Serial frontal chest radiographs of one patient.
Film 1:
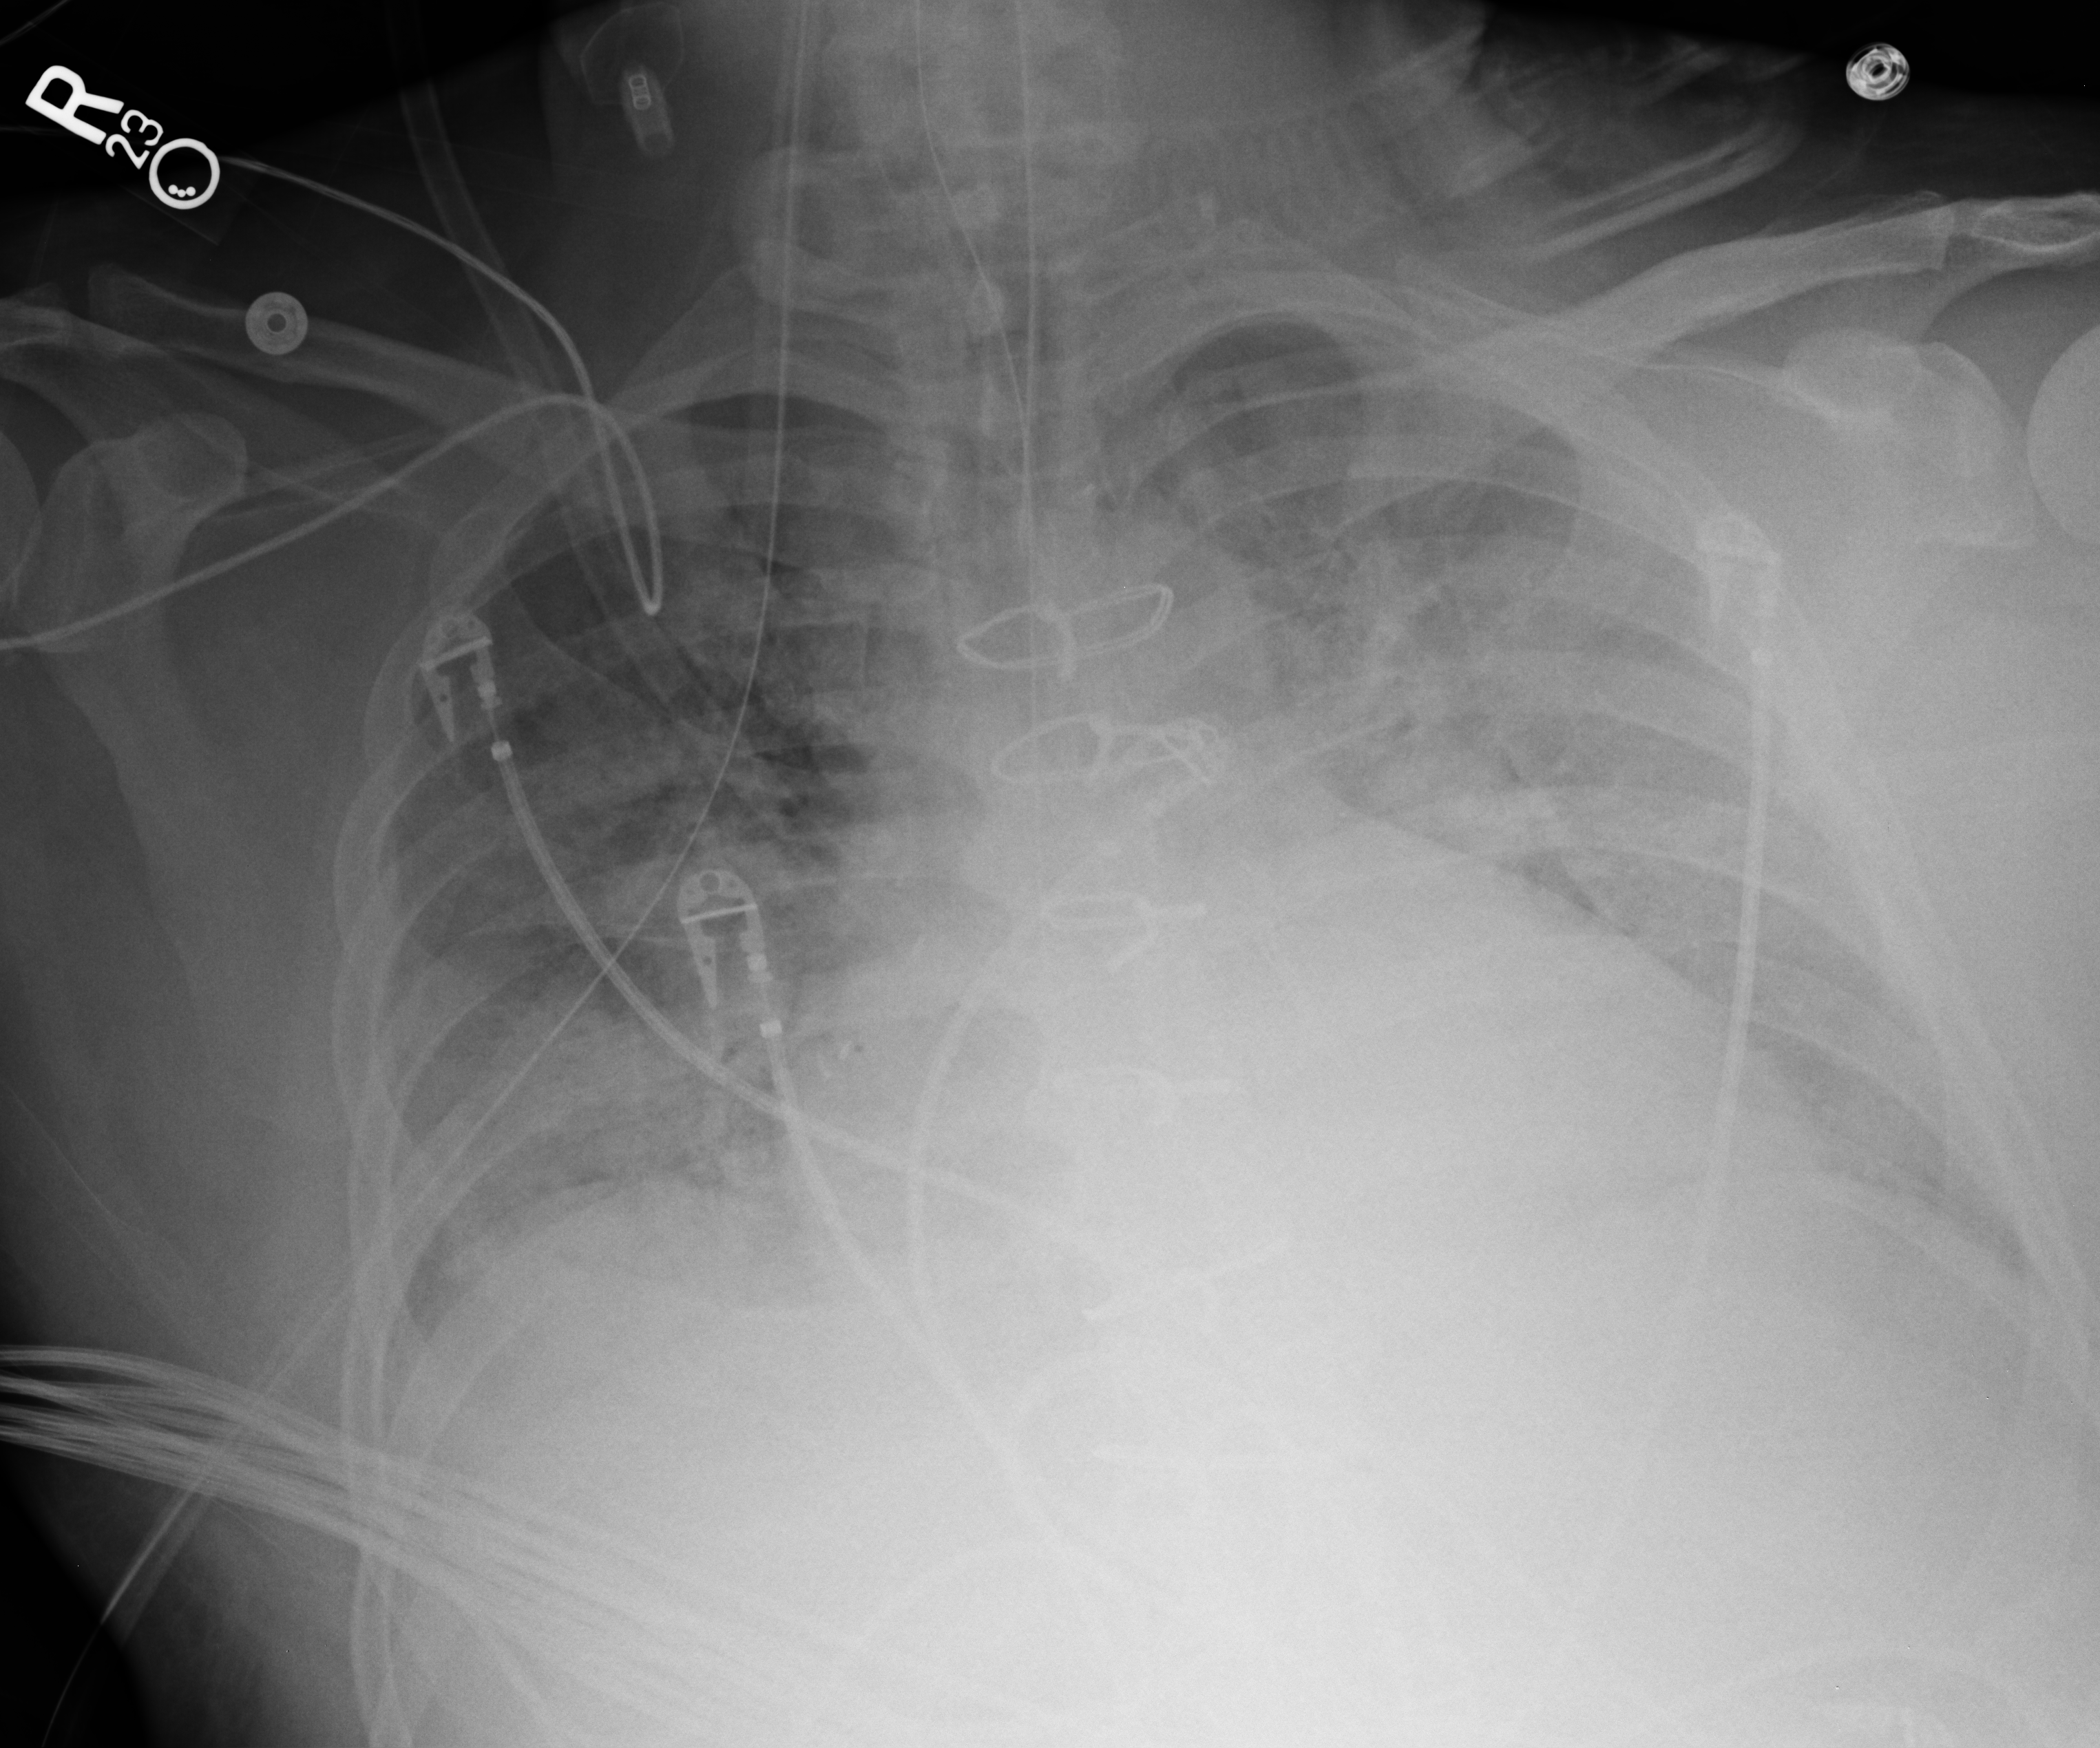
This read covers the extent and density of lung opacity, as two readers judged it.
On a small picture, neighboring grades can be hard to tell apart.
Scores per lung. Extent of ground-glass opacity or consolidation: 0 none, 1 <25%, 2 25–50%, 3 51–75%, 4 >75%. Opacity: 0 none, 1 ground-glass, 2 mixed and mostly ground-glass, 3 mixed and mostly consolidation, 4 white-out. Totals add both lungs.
{"reads": [{"right_extent": 3, "right_opacity": 1, "left_extent": 3, "left_opacity": 1}, {"right_extent": 3, "right_opacity": 1, "left_extent": 4, "left_opacity": 1}]}
Note: possible layering effusions.
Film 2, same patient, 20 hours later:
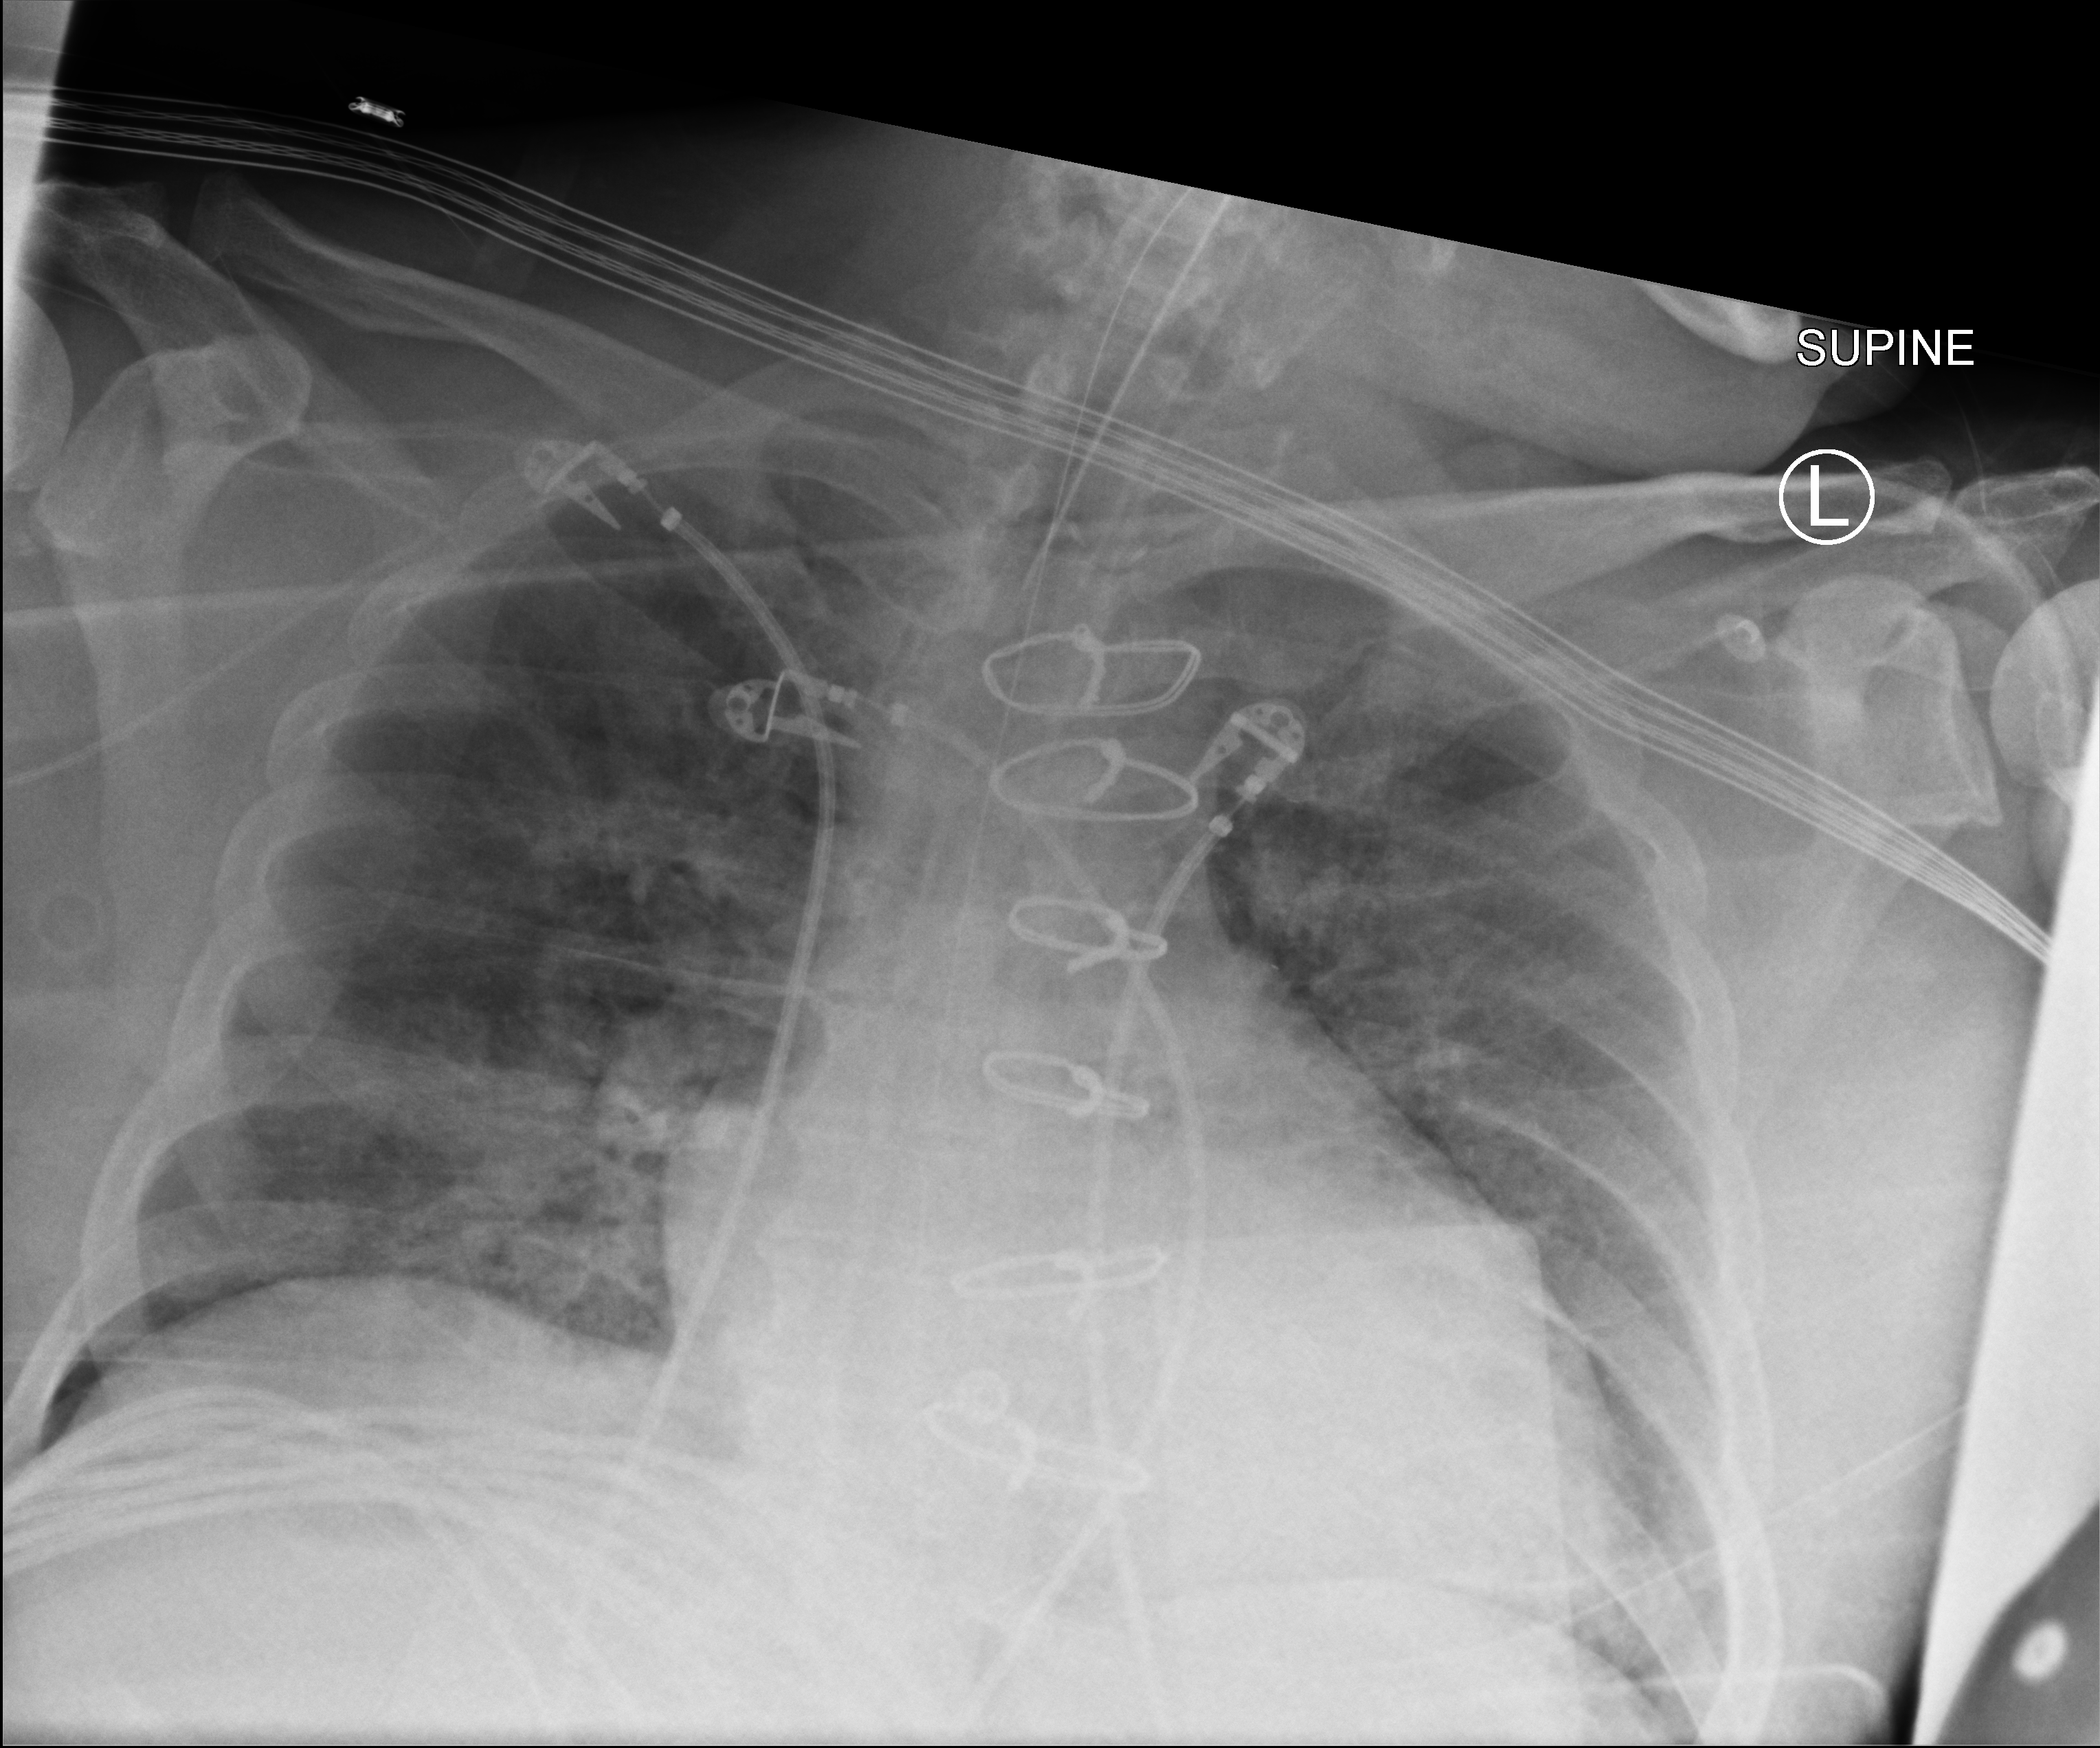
{"reads": [{"right_extent": 3, "right_opacity": 1, "left_extent": 3, "left_opacity": 1}, {"right_extent": 2, "right_opacity": 1, "left_extent": 4, "left_opacity": 1}]}
Mean total extent fell from 6.5 of 8 on the first film to 6 on the last.